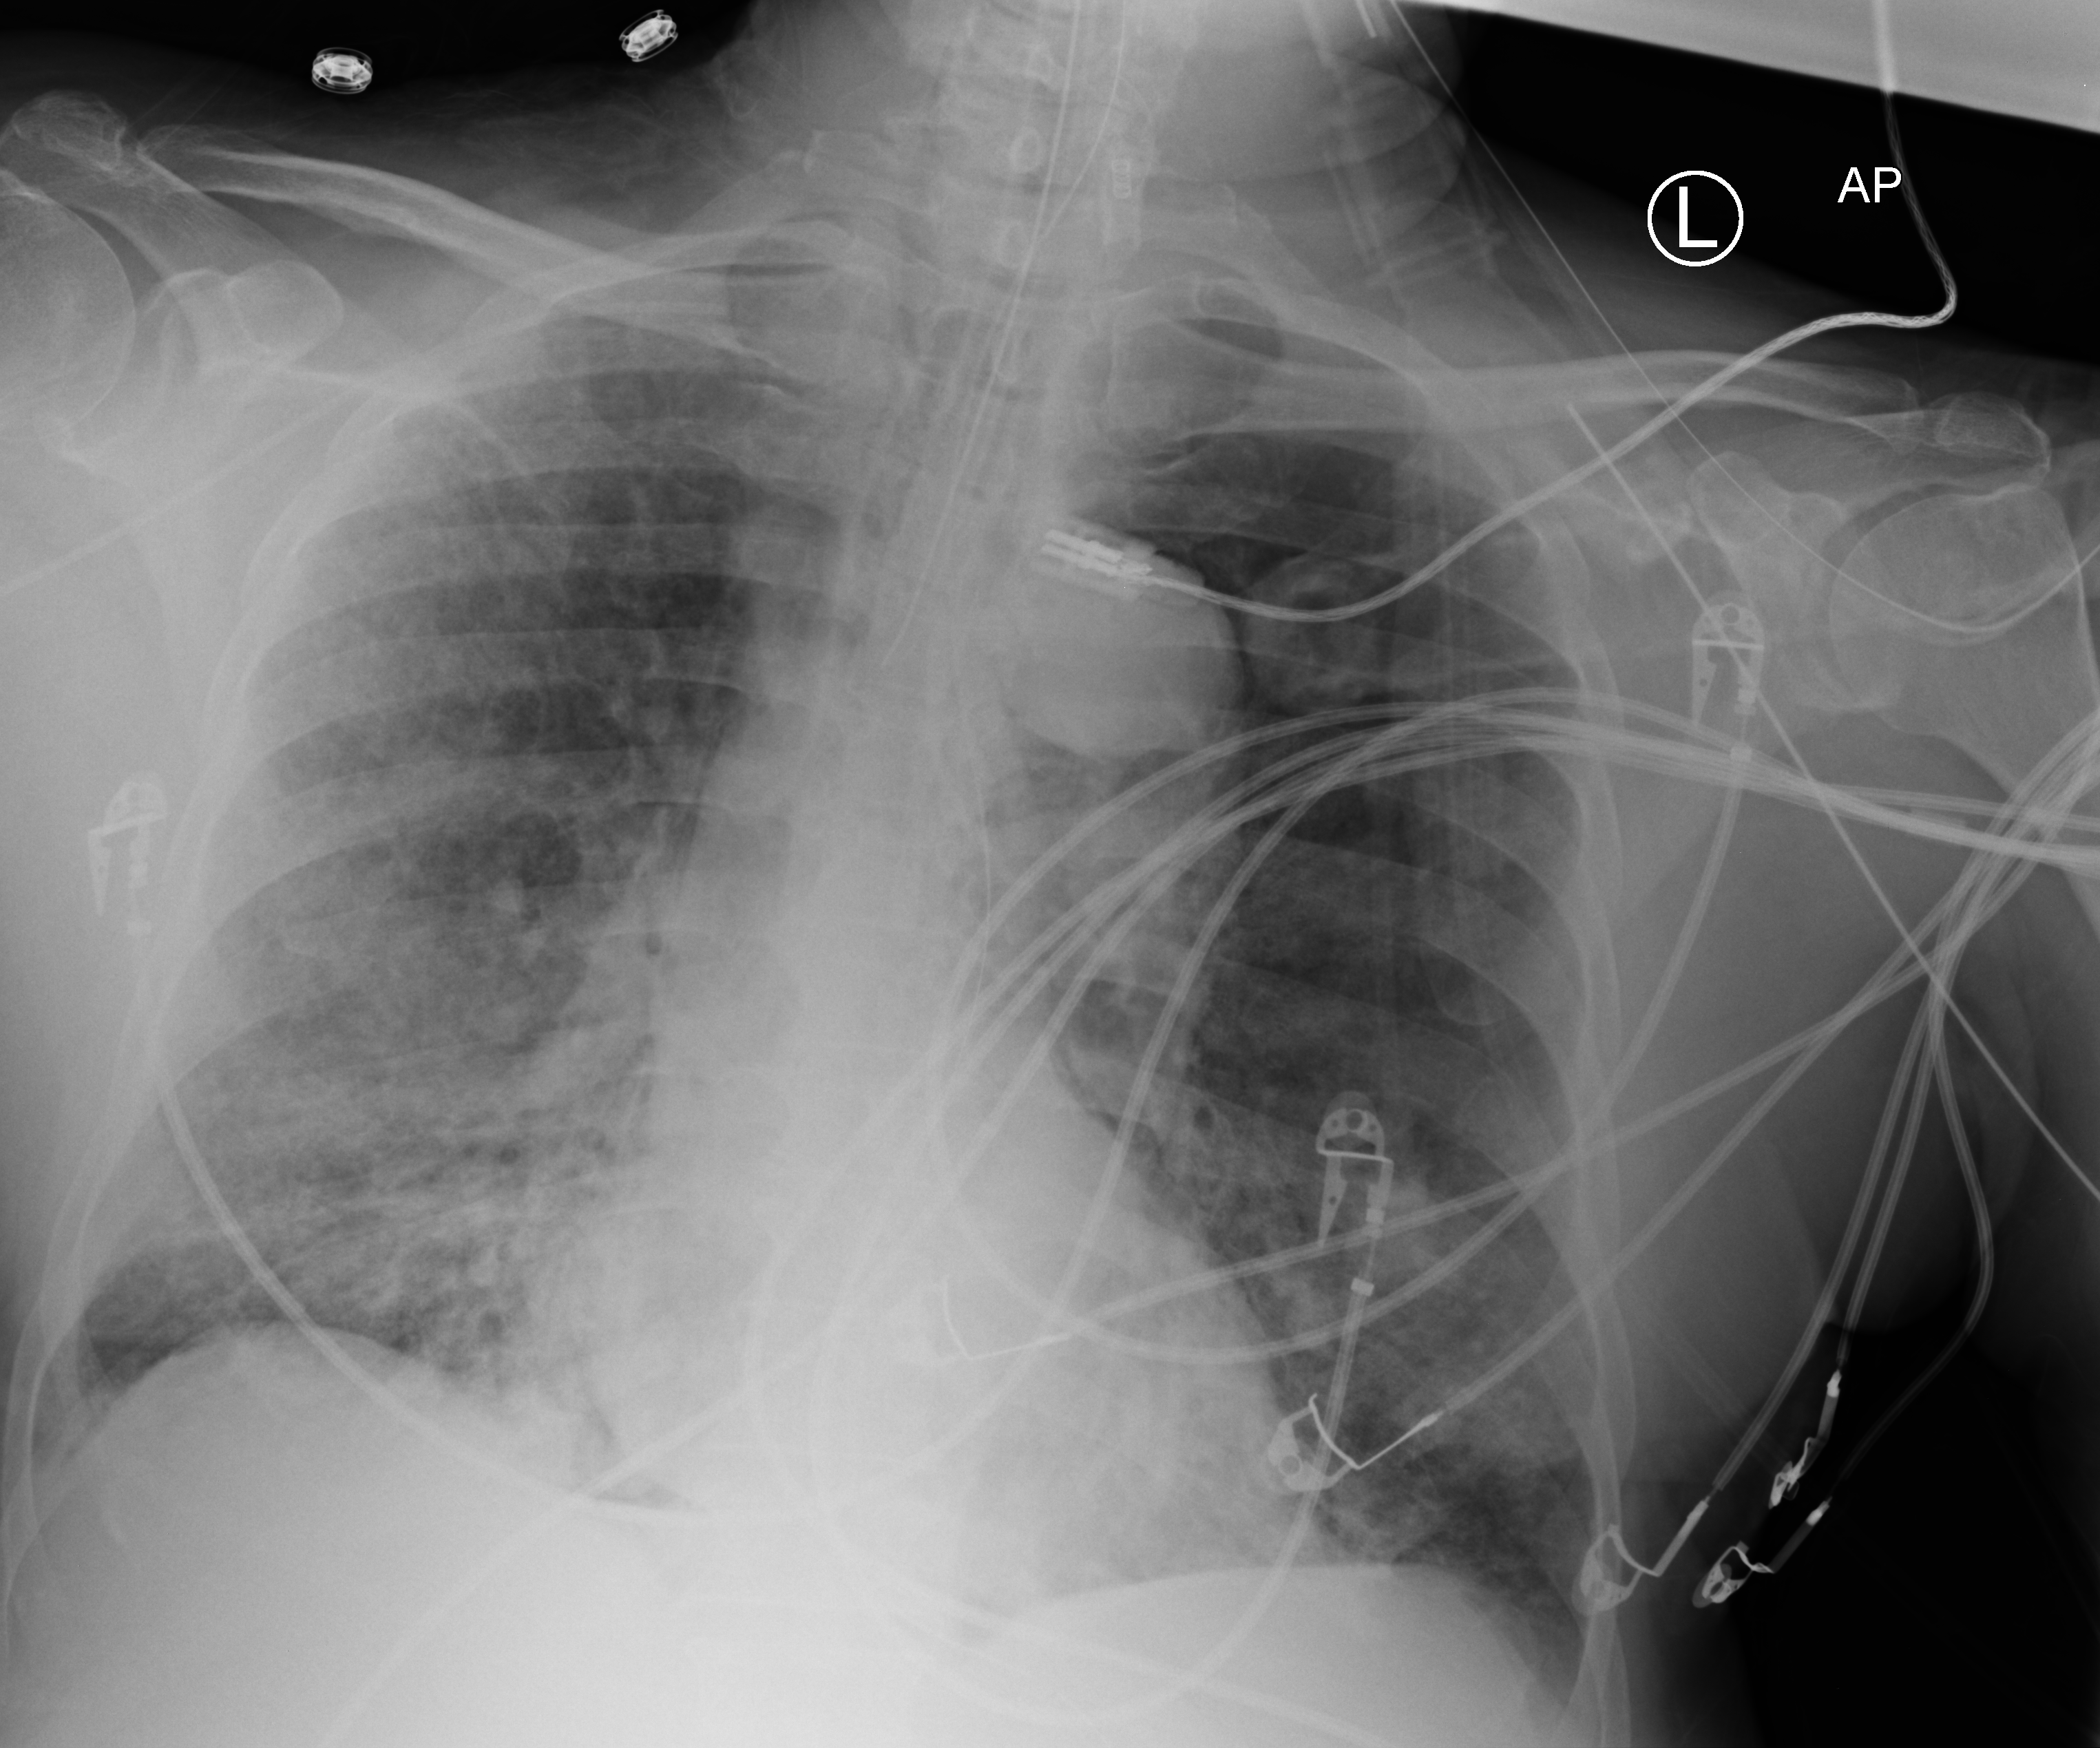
Chest X-ray, frontal view.
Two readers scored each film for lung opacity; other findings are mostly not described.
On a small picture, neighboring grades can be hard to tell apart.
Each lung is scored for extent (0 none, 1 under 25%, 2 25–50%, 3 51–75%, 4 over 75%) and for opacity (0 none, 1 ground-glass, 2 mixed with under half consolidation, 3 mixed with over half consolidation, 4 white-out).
Reader 1: extent right 3, left 2 (total 5); opacity right 2, left 2 (total 4).
Reader 2: extent right 3, left 2 (total 5); opacity right 2, left 3 (total 5).